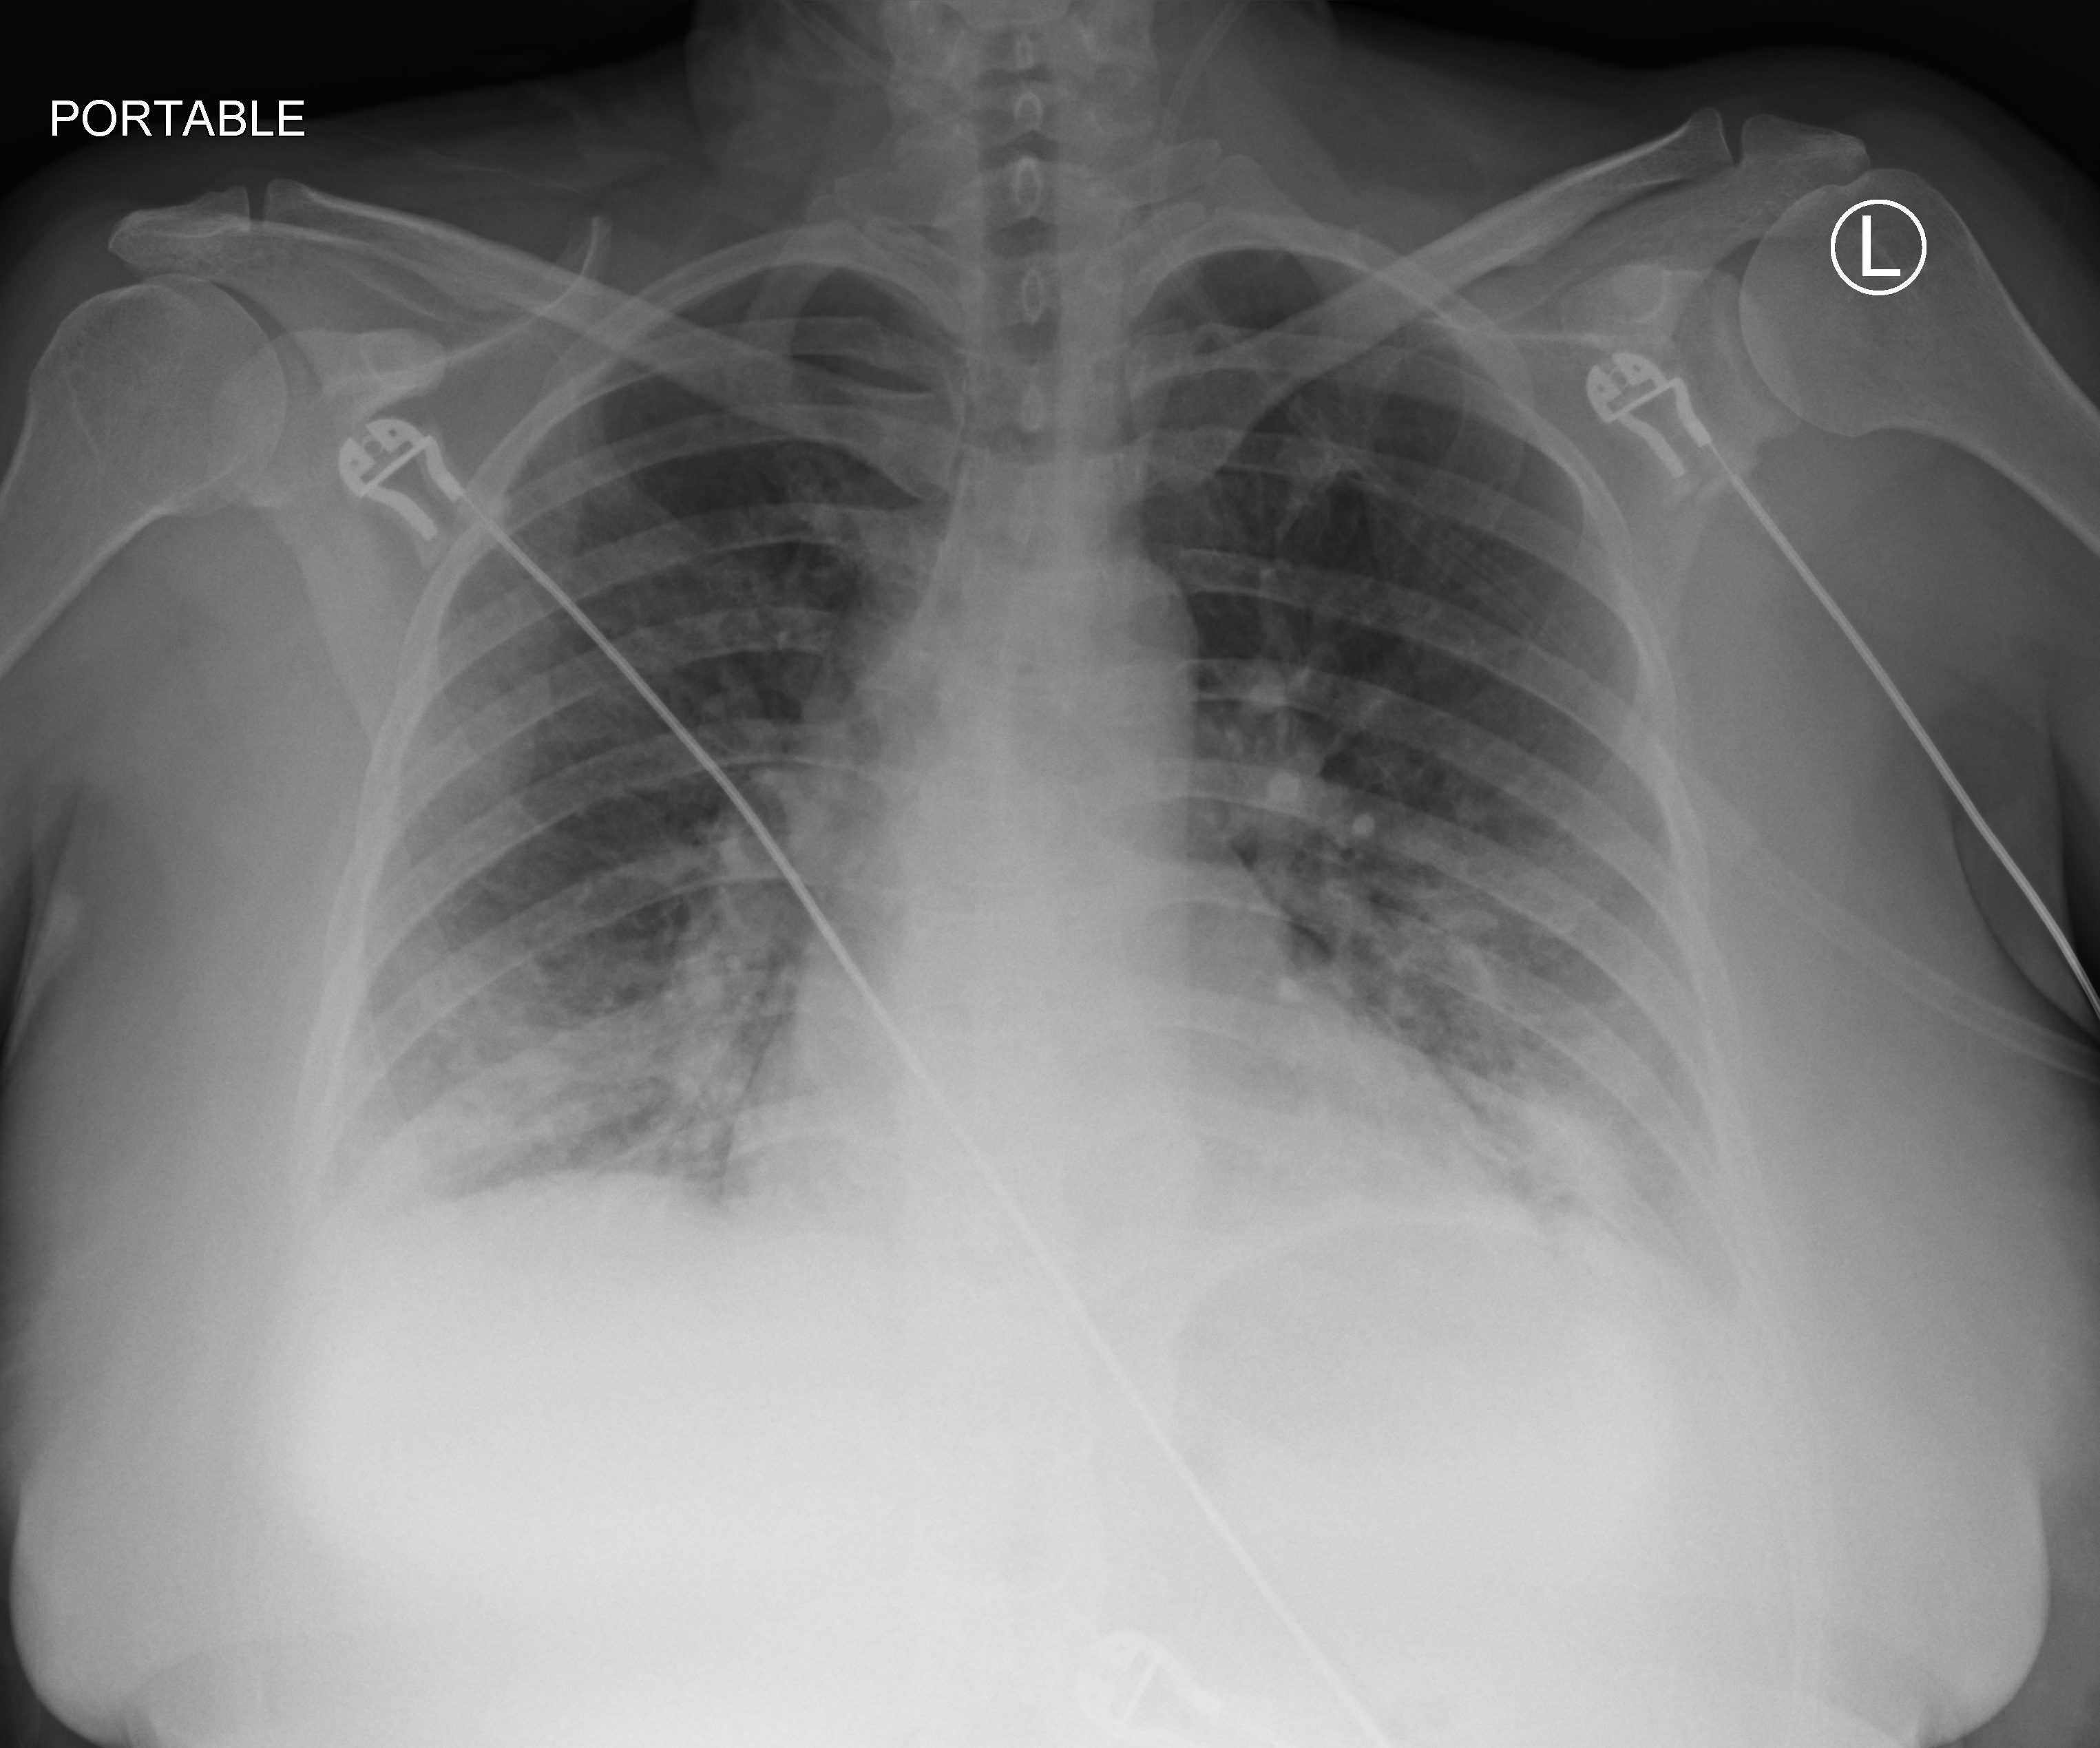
Frontal chest film.
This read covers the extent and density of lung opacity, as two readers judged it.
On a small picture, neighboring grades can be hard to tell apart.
Right lung: mixed opacity, mostly ground-glass, involving 25–50%. Left lung: one reader saw mixed opacity, mostly ground-glass, involving 25–50%; the other saw mixed opacity, mostly consolidation, involving 25–50%.